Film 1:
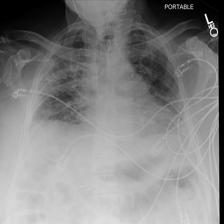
Frontal chest film.
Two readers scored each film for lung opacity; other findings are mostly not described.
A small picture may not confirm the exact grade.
Right lung: ground-glass opacity, involving 51–100% (readers differ). Left lung: one reader saw ground-glass opacity, involving 51–75%; the other saw mixed opacity, mostly ground-glass, involving 25–50%.
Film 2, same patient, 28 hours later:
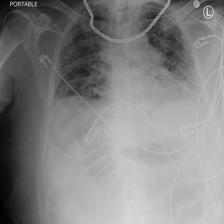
Right lung: ground-glass opacity, involving 51–75%. Left lung: one reader saw mixed opacity, mostly ground-glass, involving 51–75%; the other saw mixed opacity, mostly consolidation, involving 25–50%.
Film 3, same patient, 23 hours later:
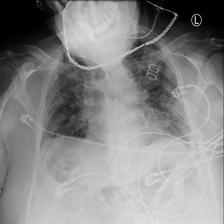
Right lung: ground-glass opacity, involving 51–75%. Left lung: one reader saw ground-glass opacity, involving 51–75%; the other saw mixed opacity, mostly ground-glass, involving 25–50%.
From the first film to the last, mean total extent fell from 6 to 5.5 of 8.